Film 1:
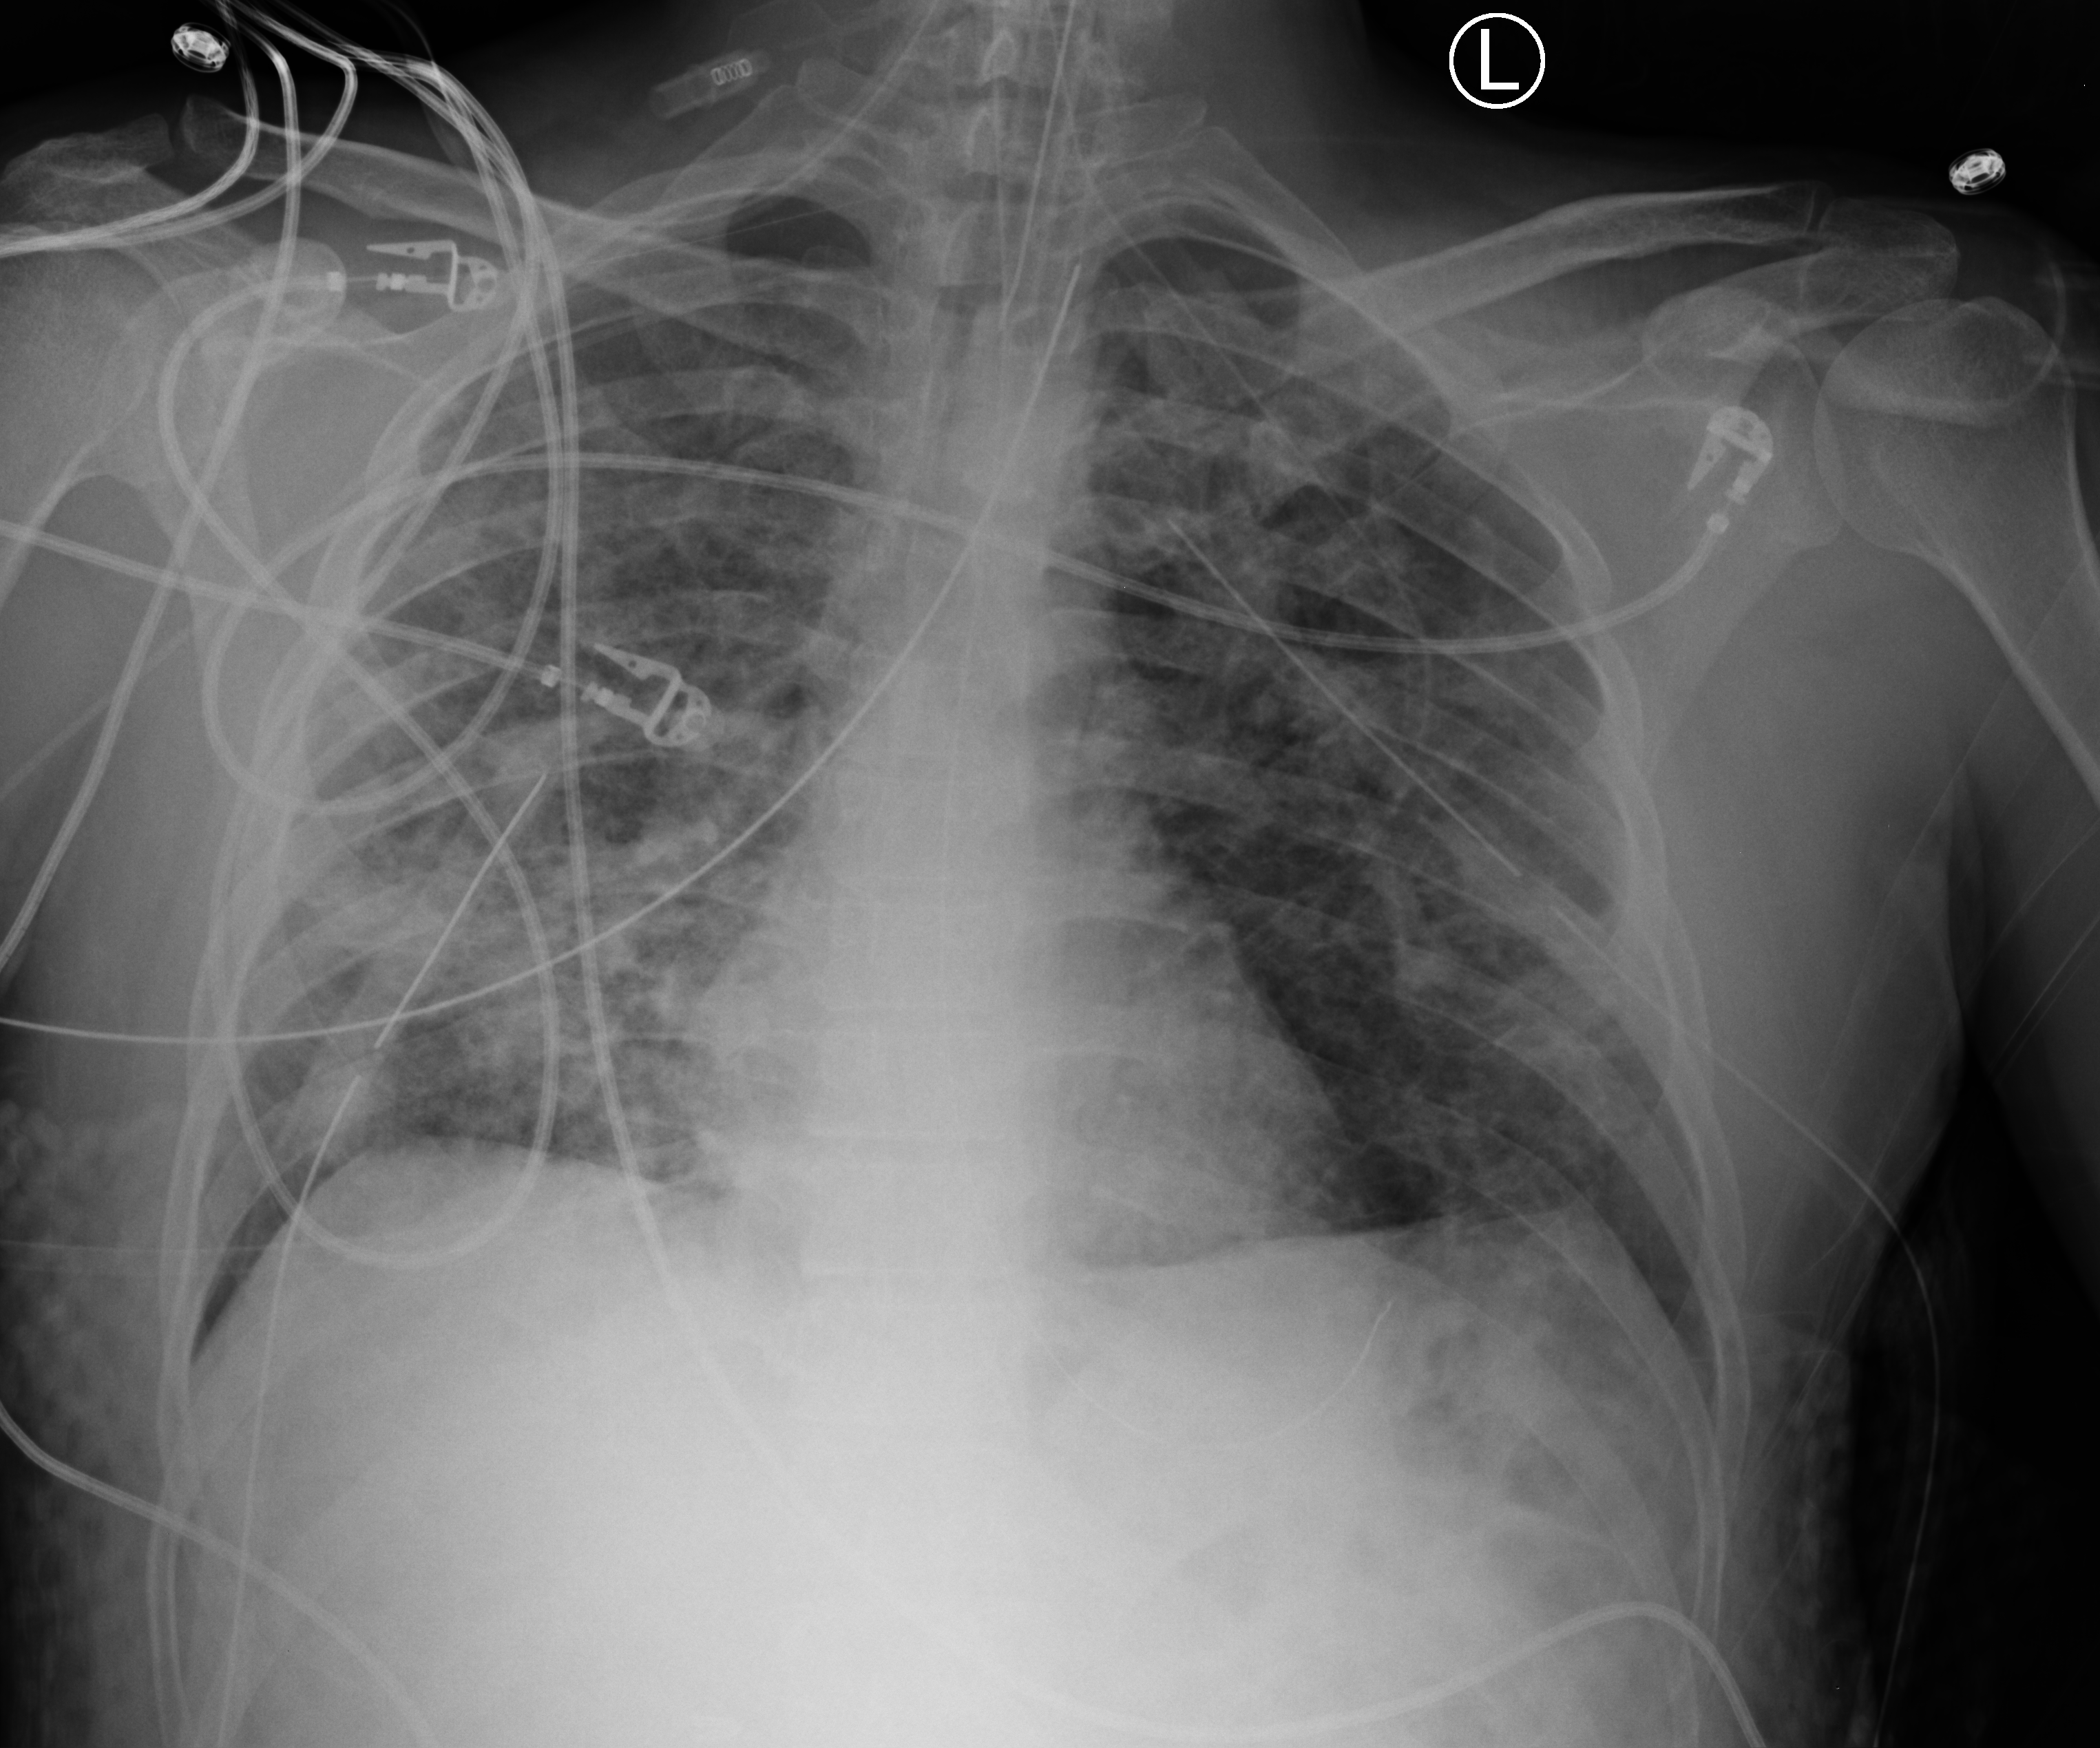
Frontal chest radiograph.
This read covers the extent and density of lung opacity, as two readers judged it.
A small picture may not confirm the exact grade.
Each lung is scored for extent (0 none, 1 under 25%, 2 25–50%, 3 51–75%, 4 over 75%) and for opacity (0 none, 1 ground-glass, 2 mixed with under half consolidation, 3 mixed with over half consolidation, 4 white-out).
Reader 1: extent right 4, left 3 (total 7); opacity right 2, left 1 (total 3).
Reader 2: extent right 3, left 2 (total 5); opacity right 1, left 1 (total 2).
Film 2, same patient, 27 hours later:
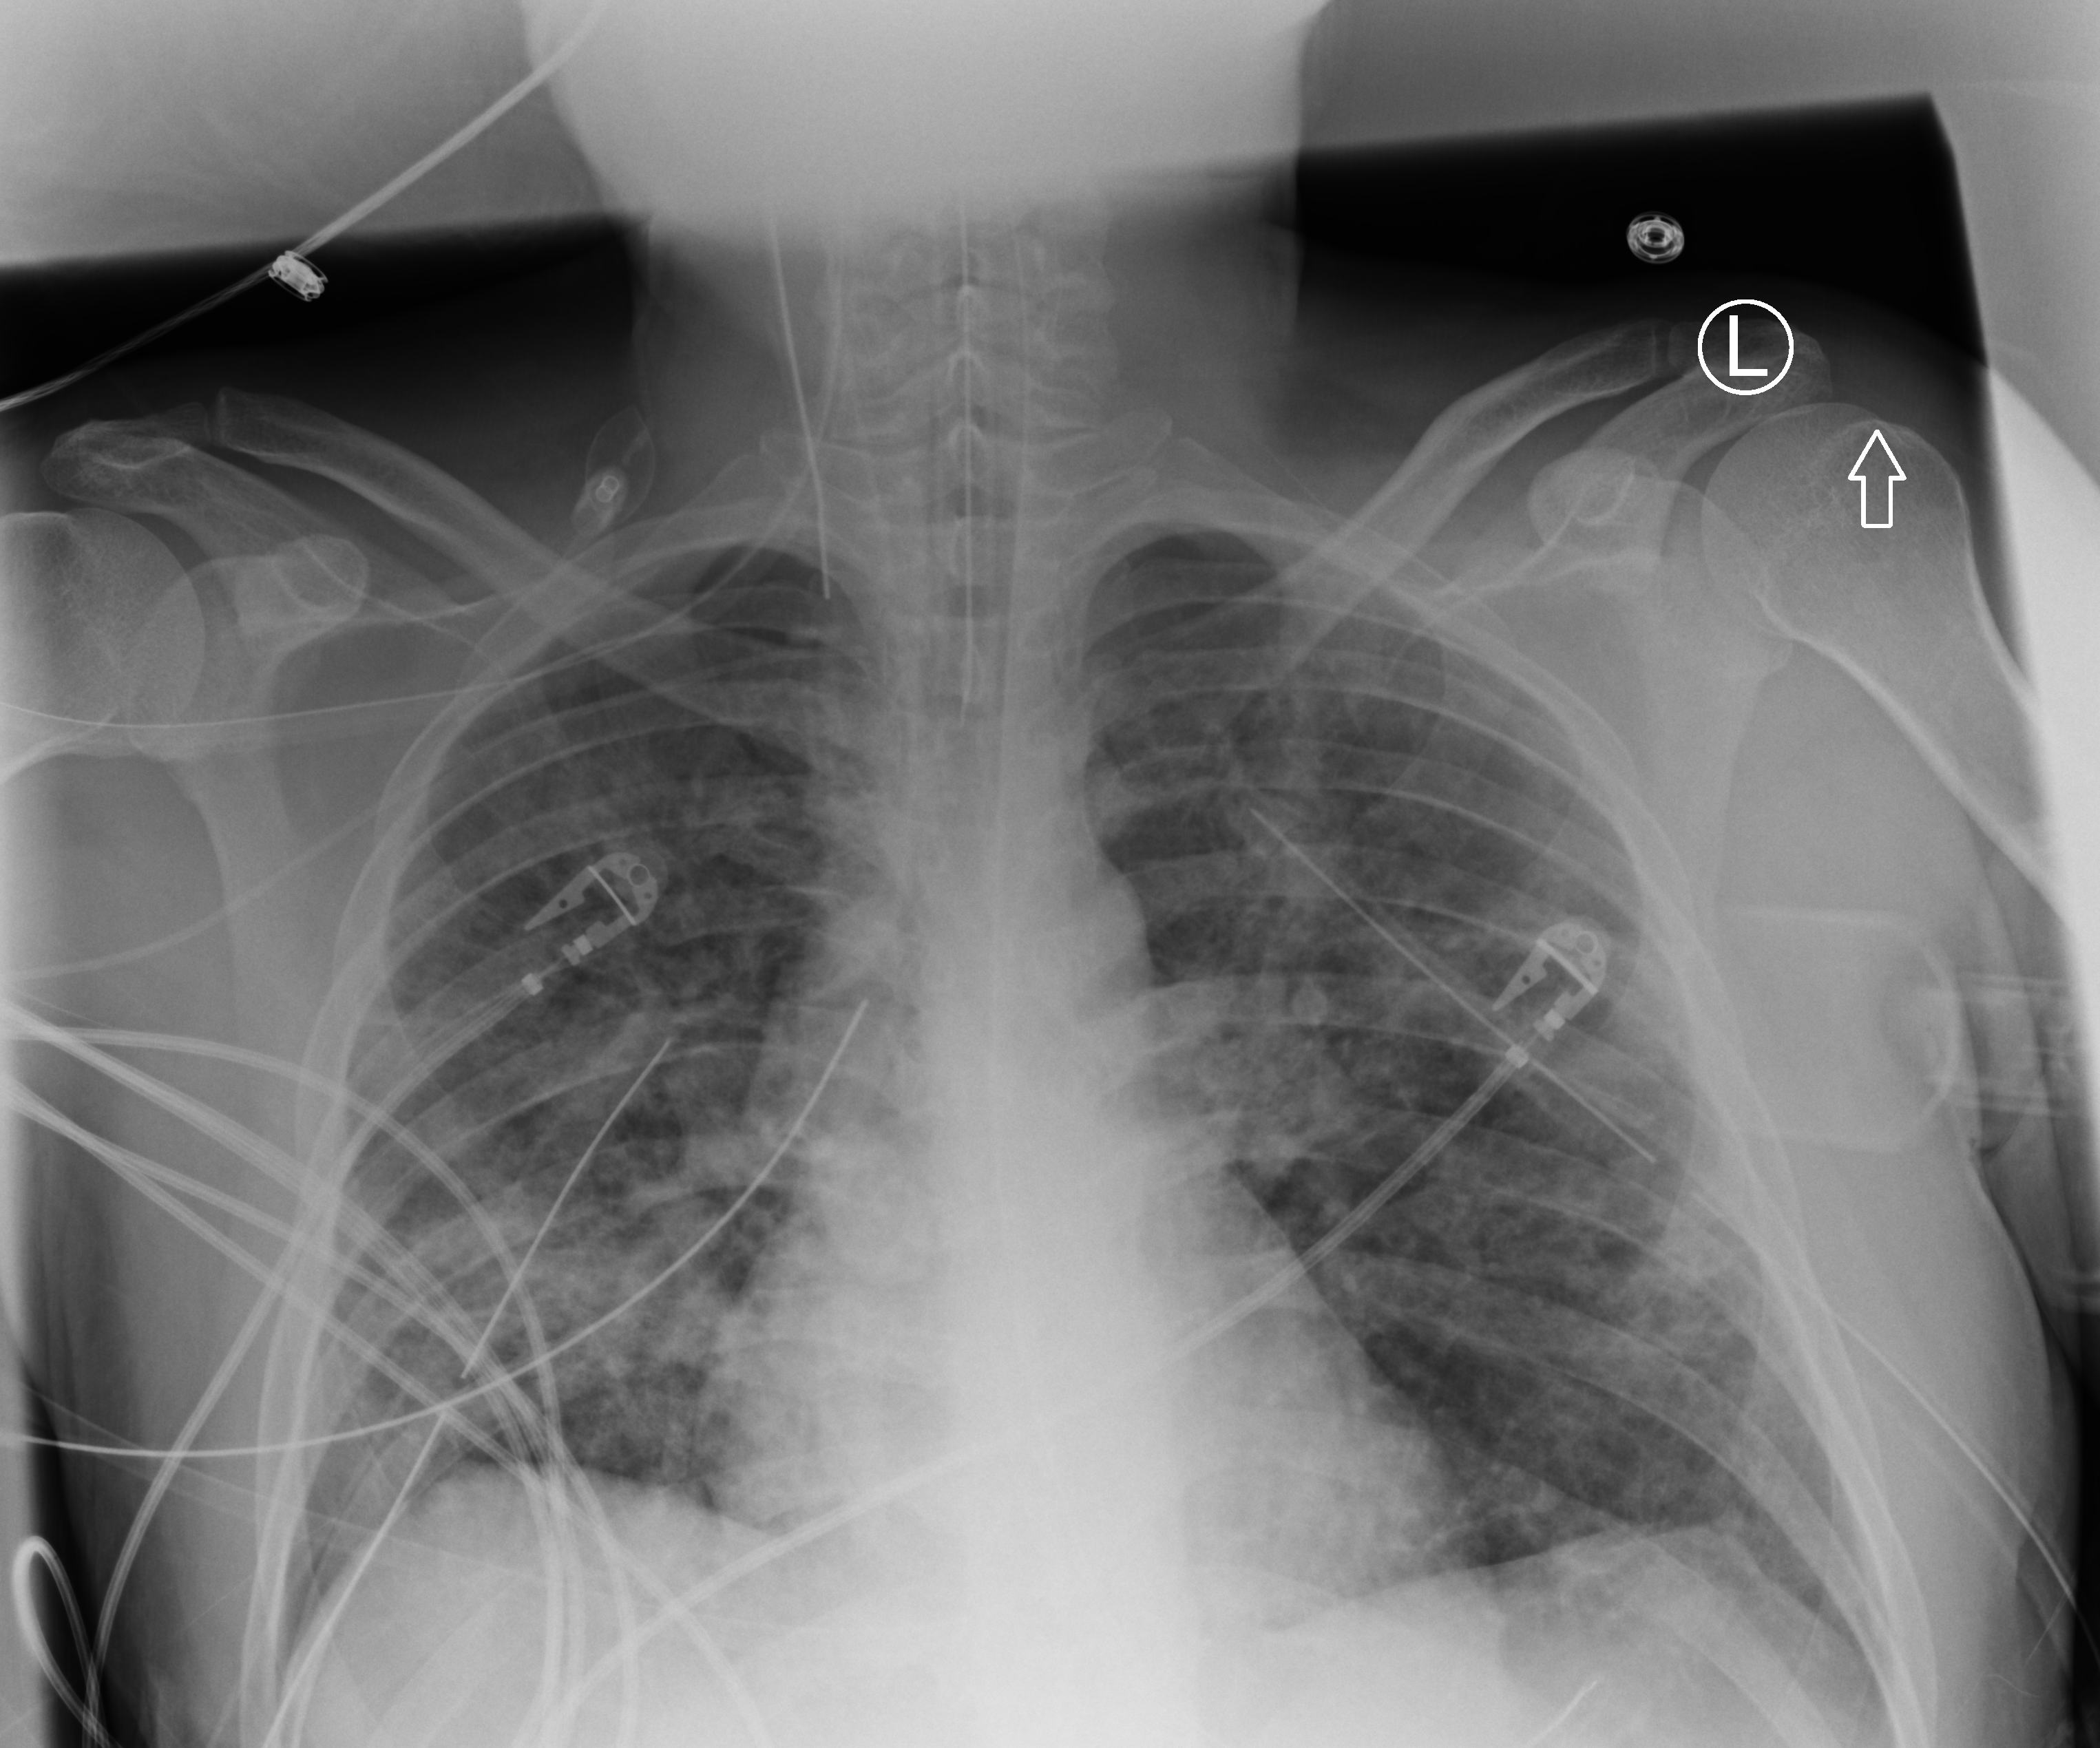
Reader 1: extent right 3, left 3 (total 6); opacity right 2, left 1 (total 3).
Reader 2: extent right 2, left 2 (total 4); opacity right 2, left 2 (total 4).
Mean total extent fell from 6 of 8 on the first film to 5 on the last.